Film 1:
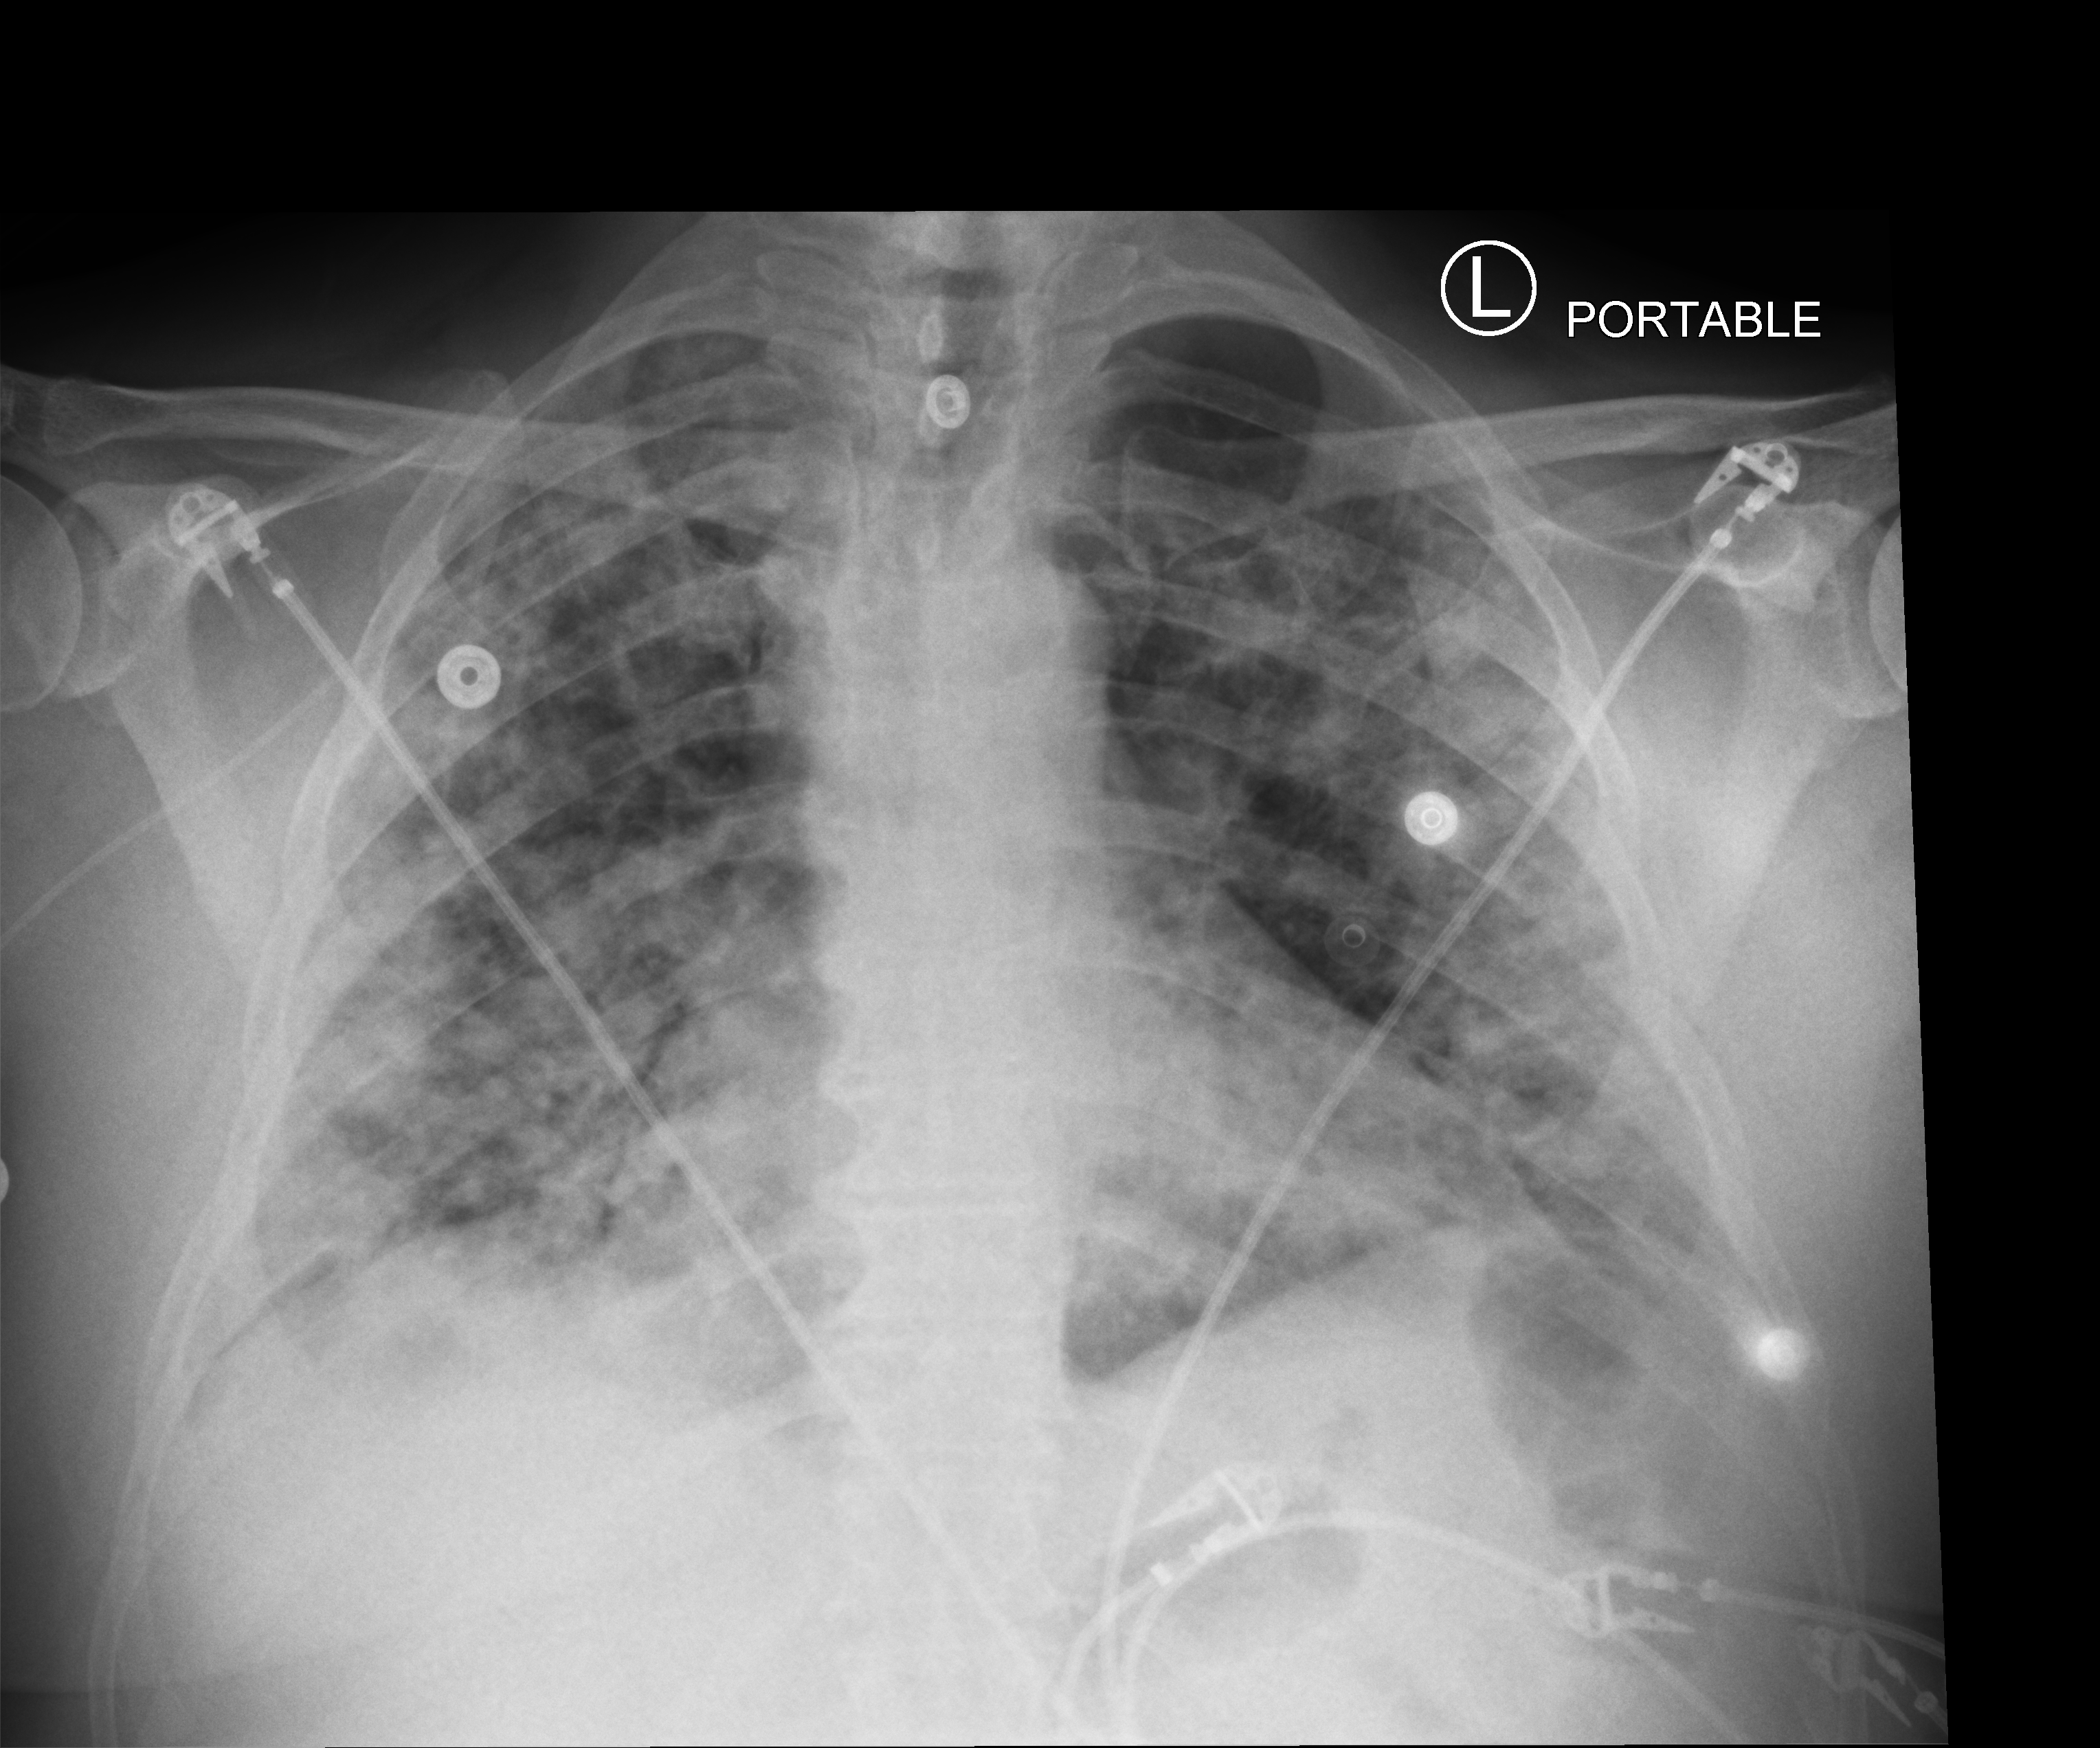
Frontal chest film.
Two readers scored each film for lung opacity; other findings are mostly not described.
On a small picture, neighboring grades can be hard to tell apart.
Right lung: mixed opacity, mostly consolidation, involving over 75%. Left lung: mixed opacity, mostly consolidation, involving over 75%.
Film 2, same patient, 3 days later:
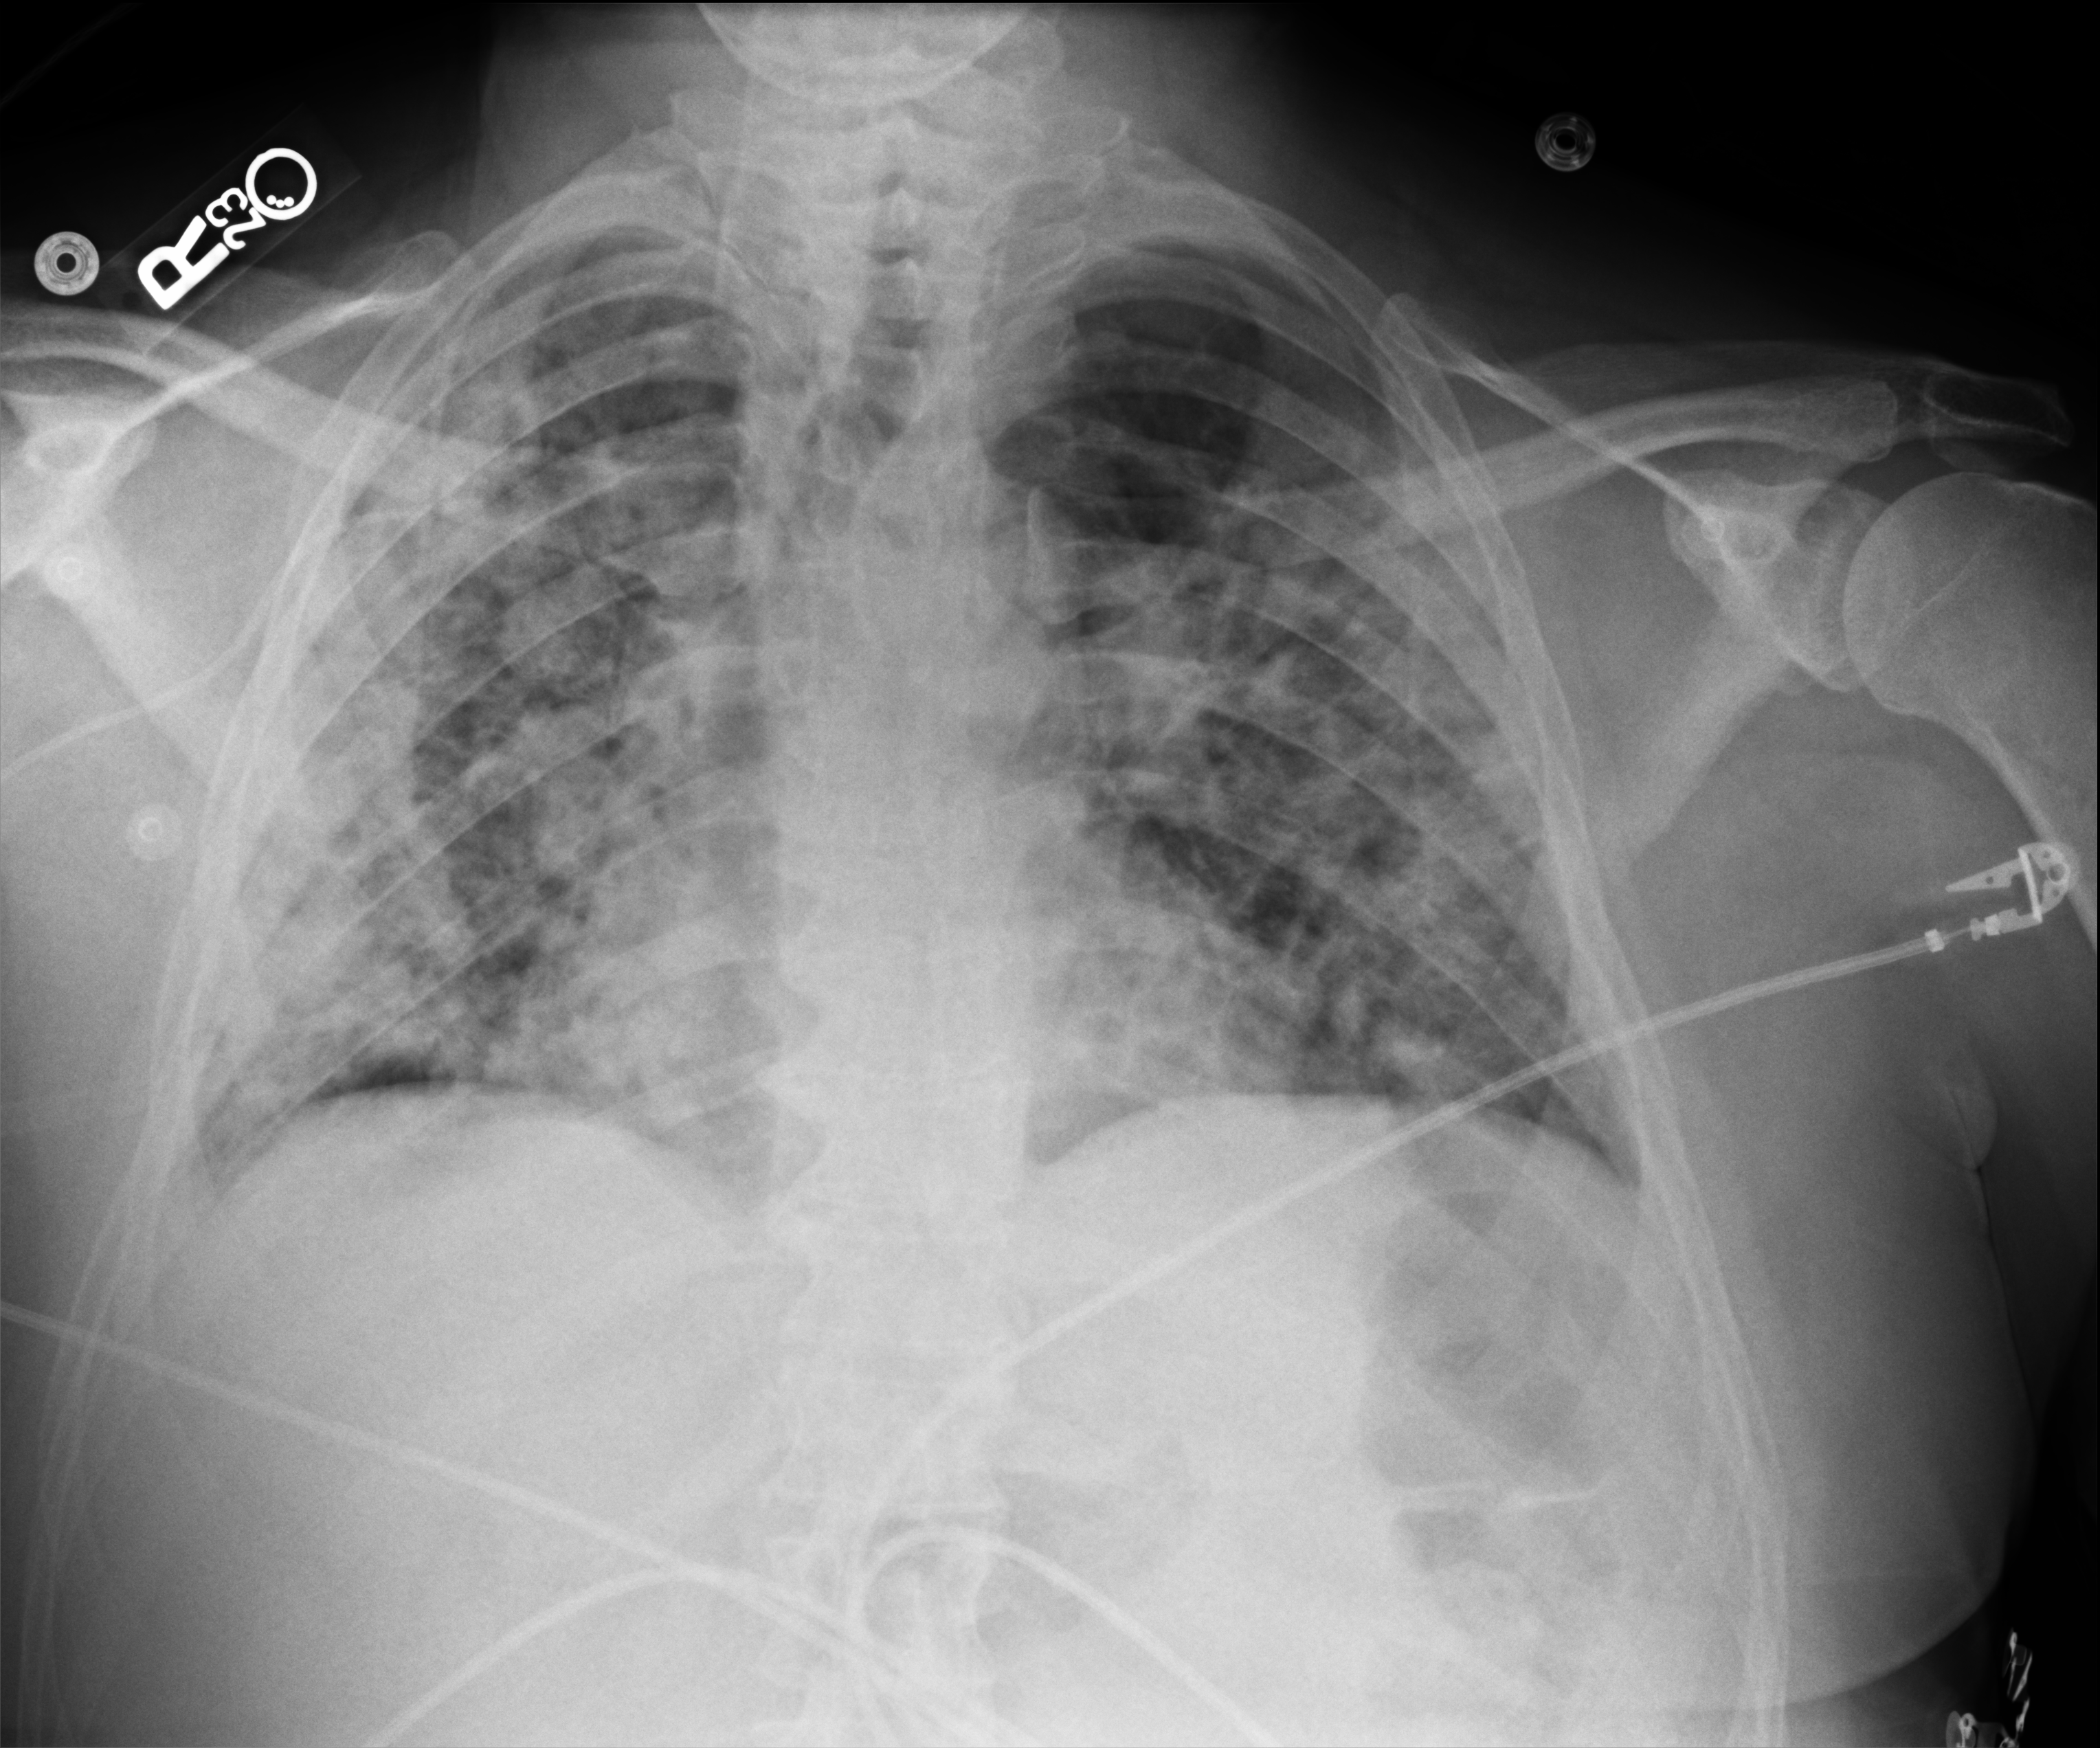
Right lung: mixed opacity, mostly consolidation, involving over 75%. Left lung: mixed opacity, mostly consolidation, involving over 75%.
Mean total extent is 8 of 8 on both the first and the last film.